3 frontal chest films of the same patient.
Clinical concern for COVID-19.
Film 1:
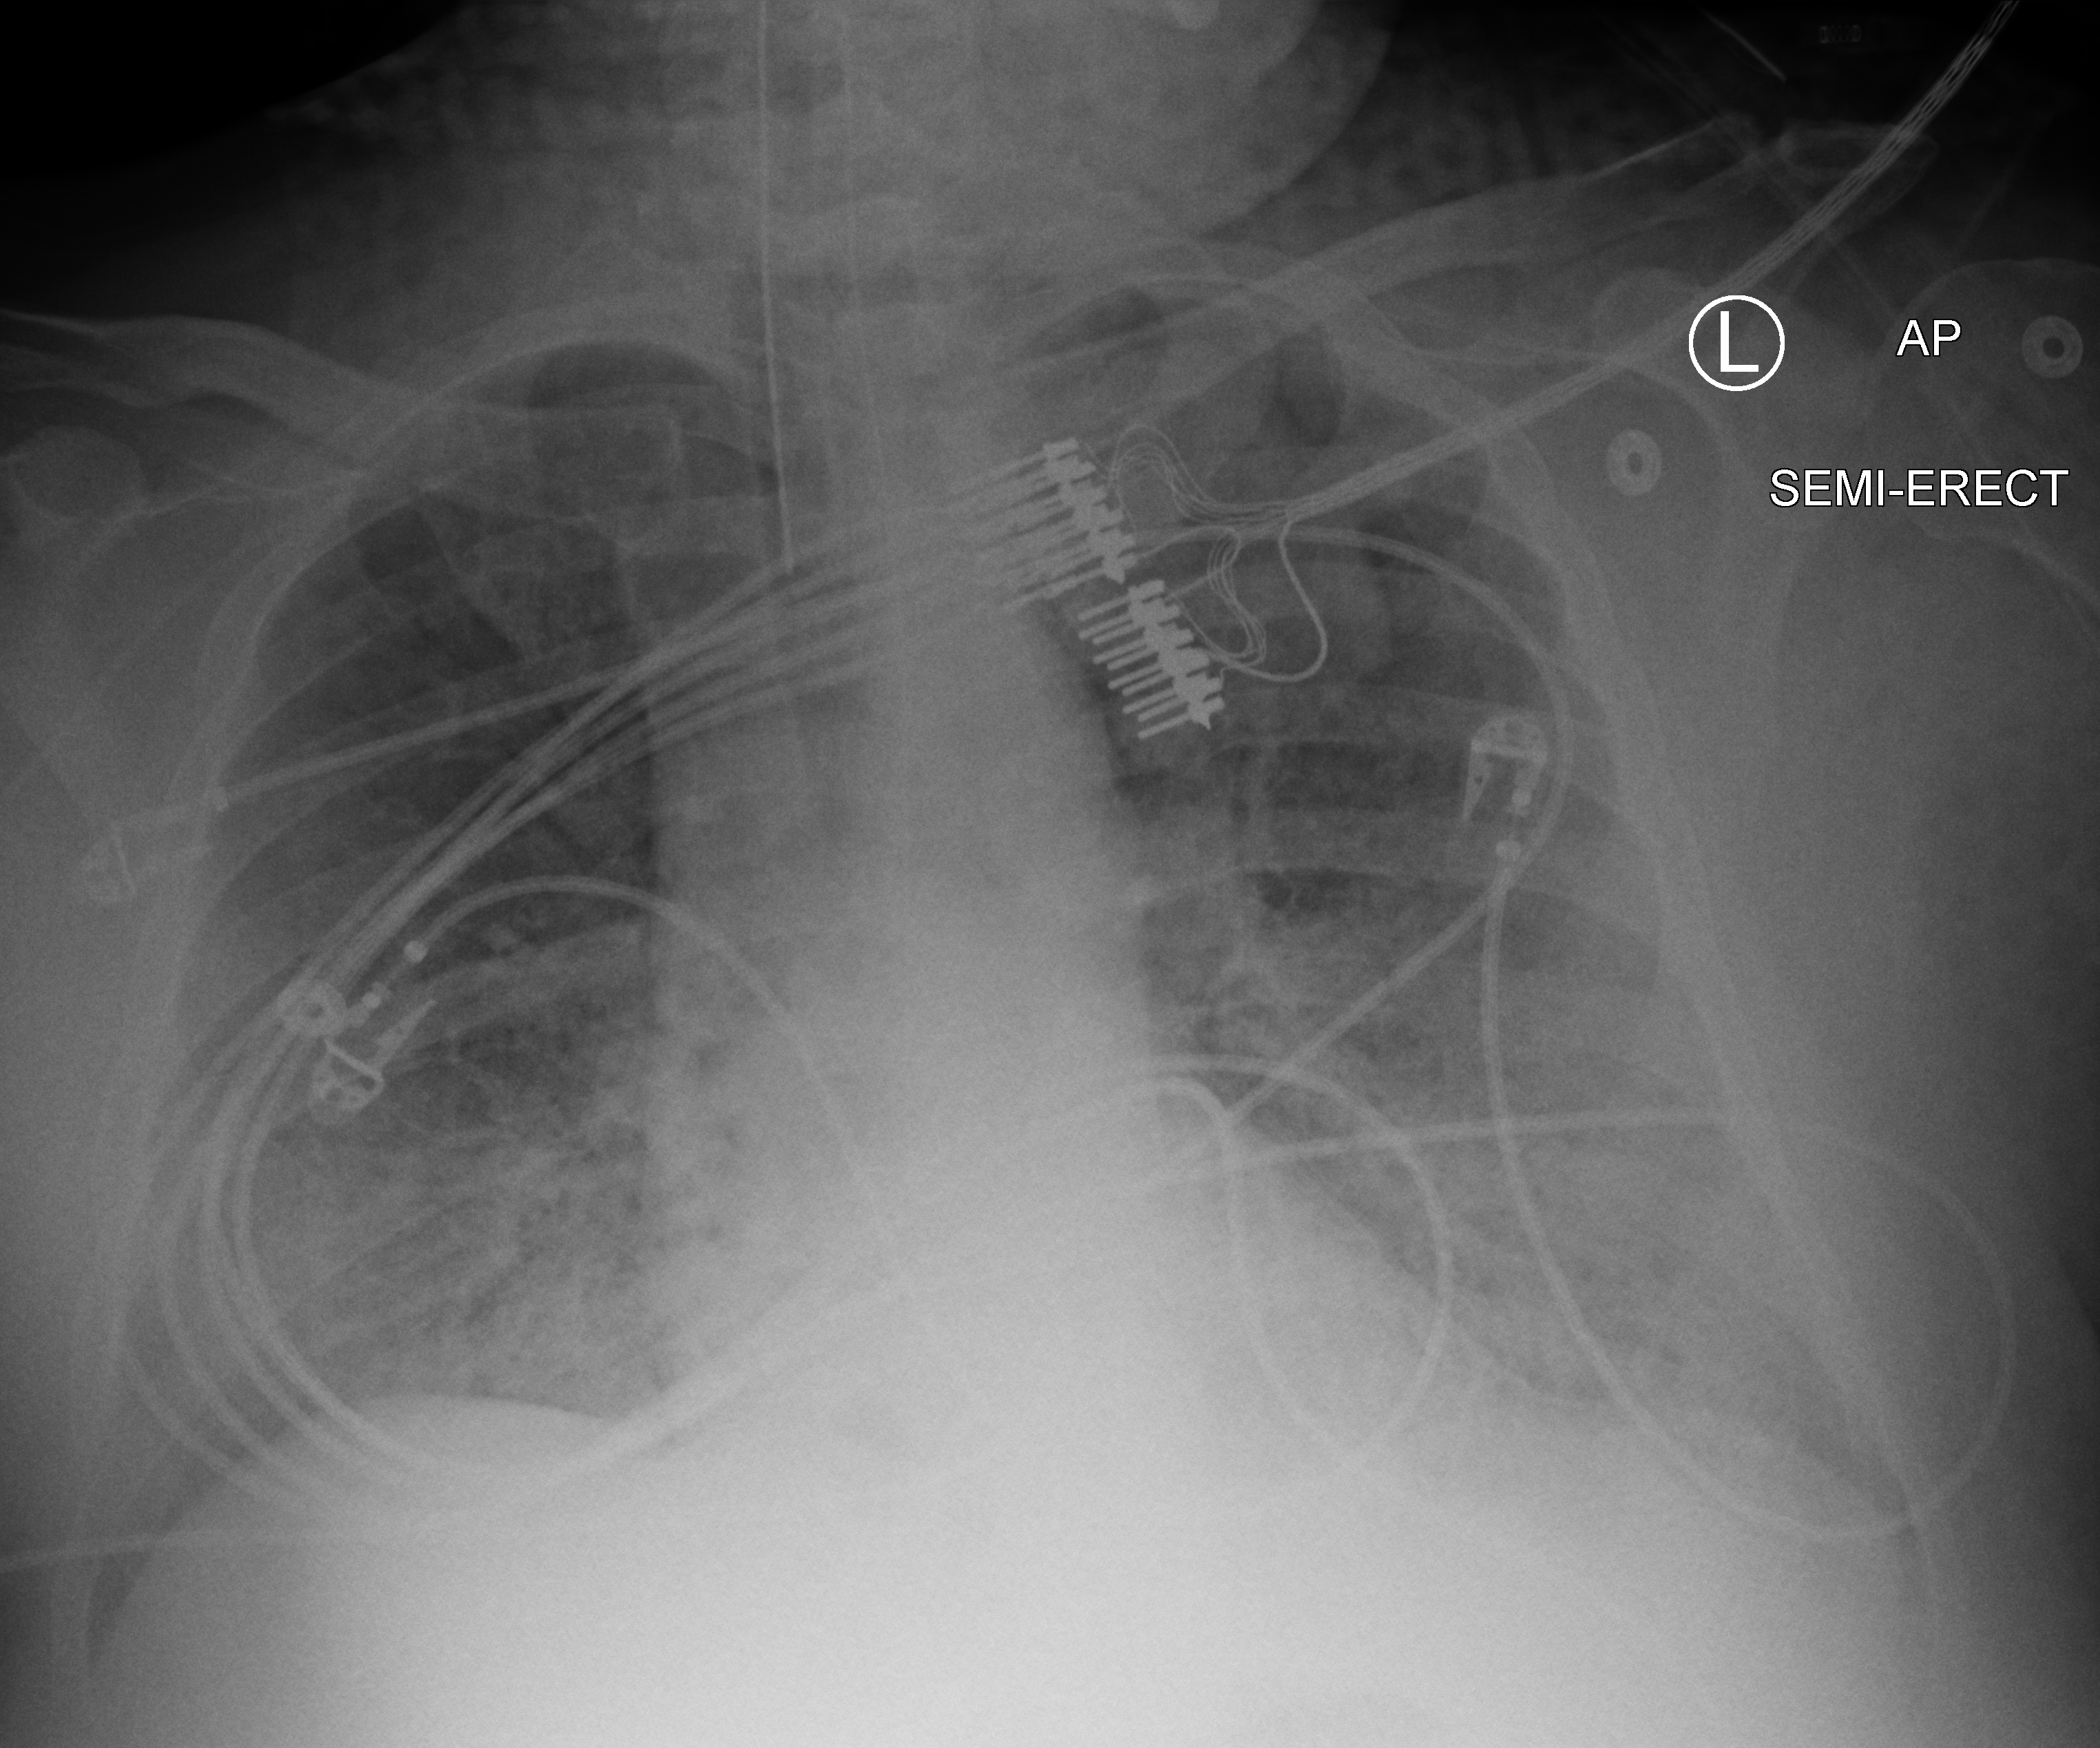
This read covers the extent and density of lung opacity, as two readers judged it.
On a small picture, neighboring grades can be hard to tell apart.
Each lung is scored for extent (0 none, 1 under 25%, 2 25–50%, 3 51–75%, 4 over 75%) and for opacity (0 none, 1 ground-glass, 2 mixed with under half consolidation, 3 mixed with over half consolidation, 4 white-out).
Reader 1: extent right 4, left 4 (total 8); opacity right 3, left 4 (total 7).
Reader 2: extent right 4, left 4 (total 8); opacity right 3, left 3 (total 6).
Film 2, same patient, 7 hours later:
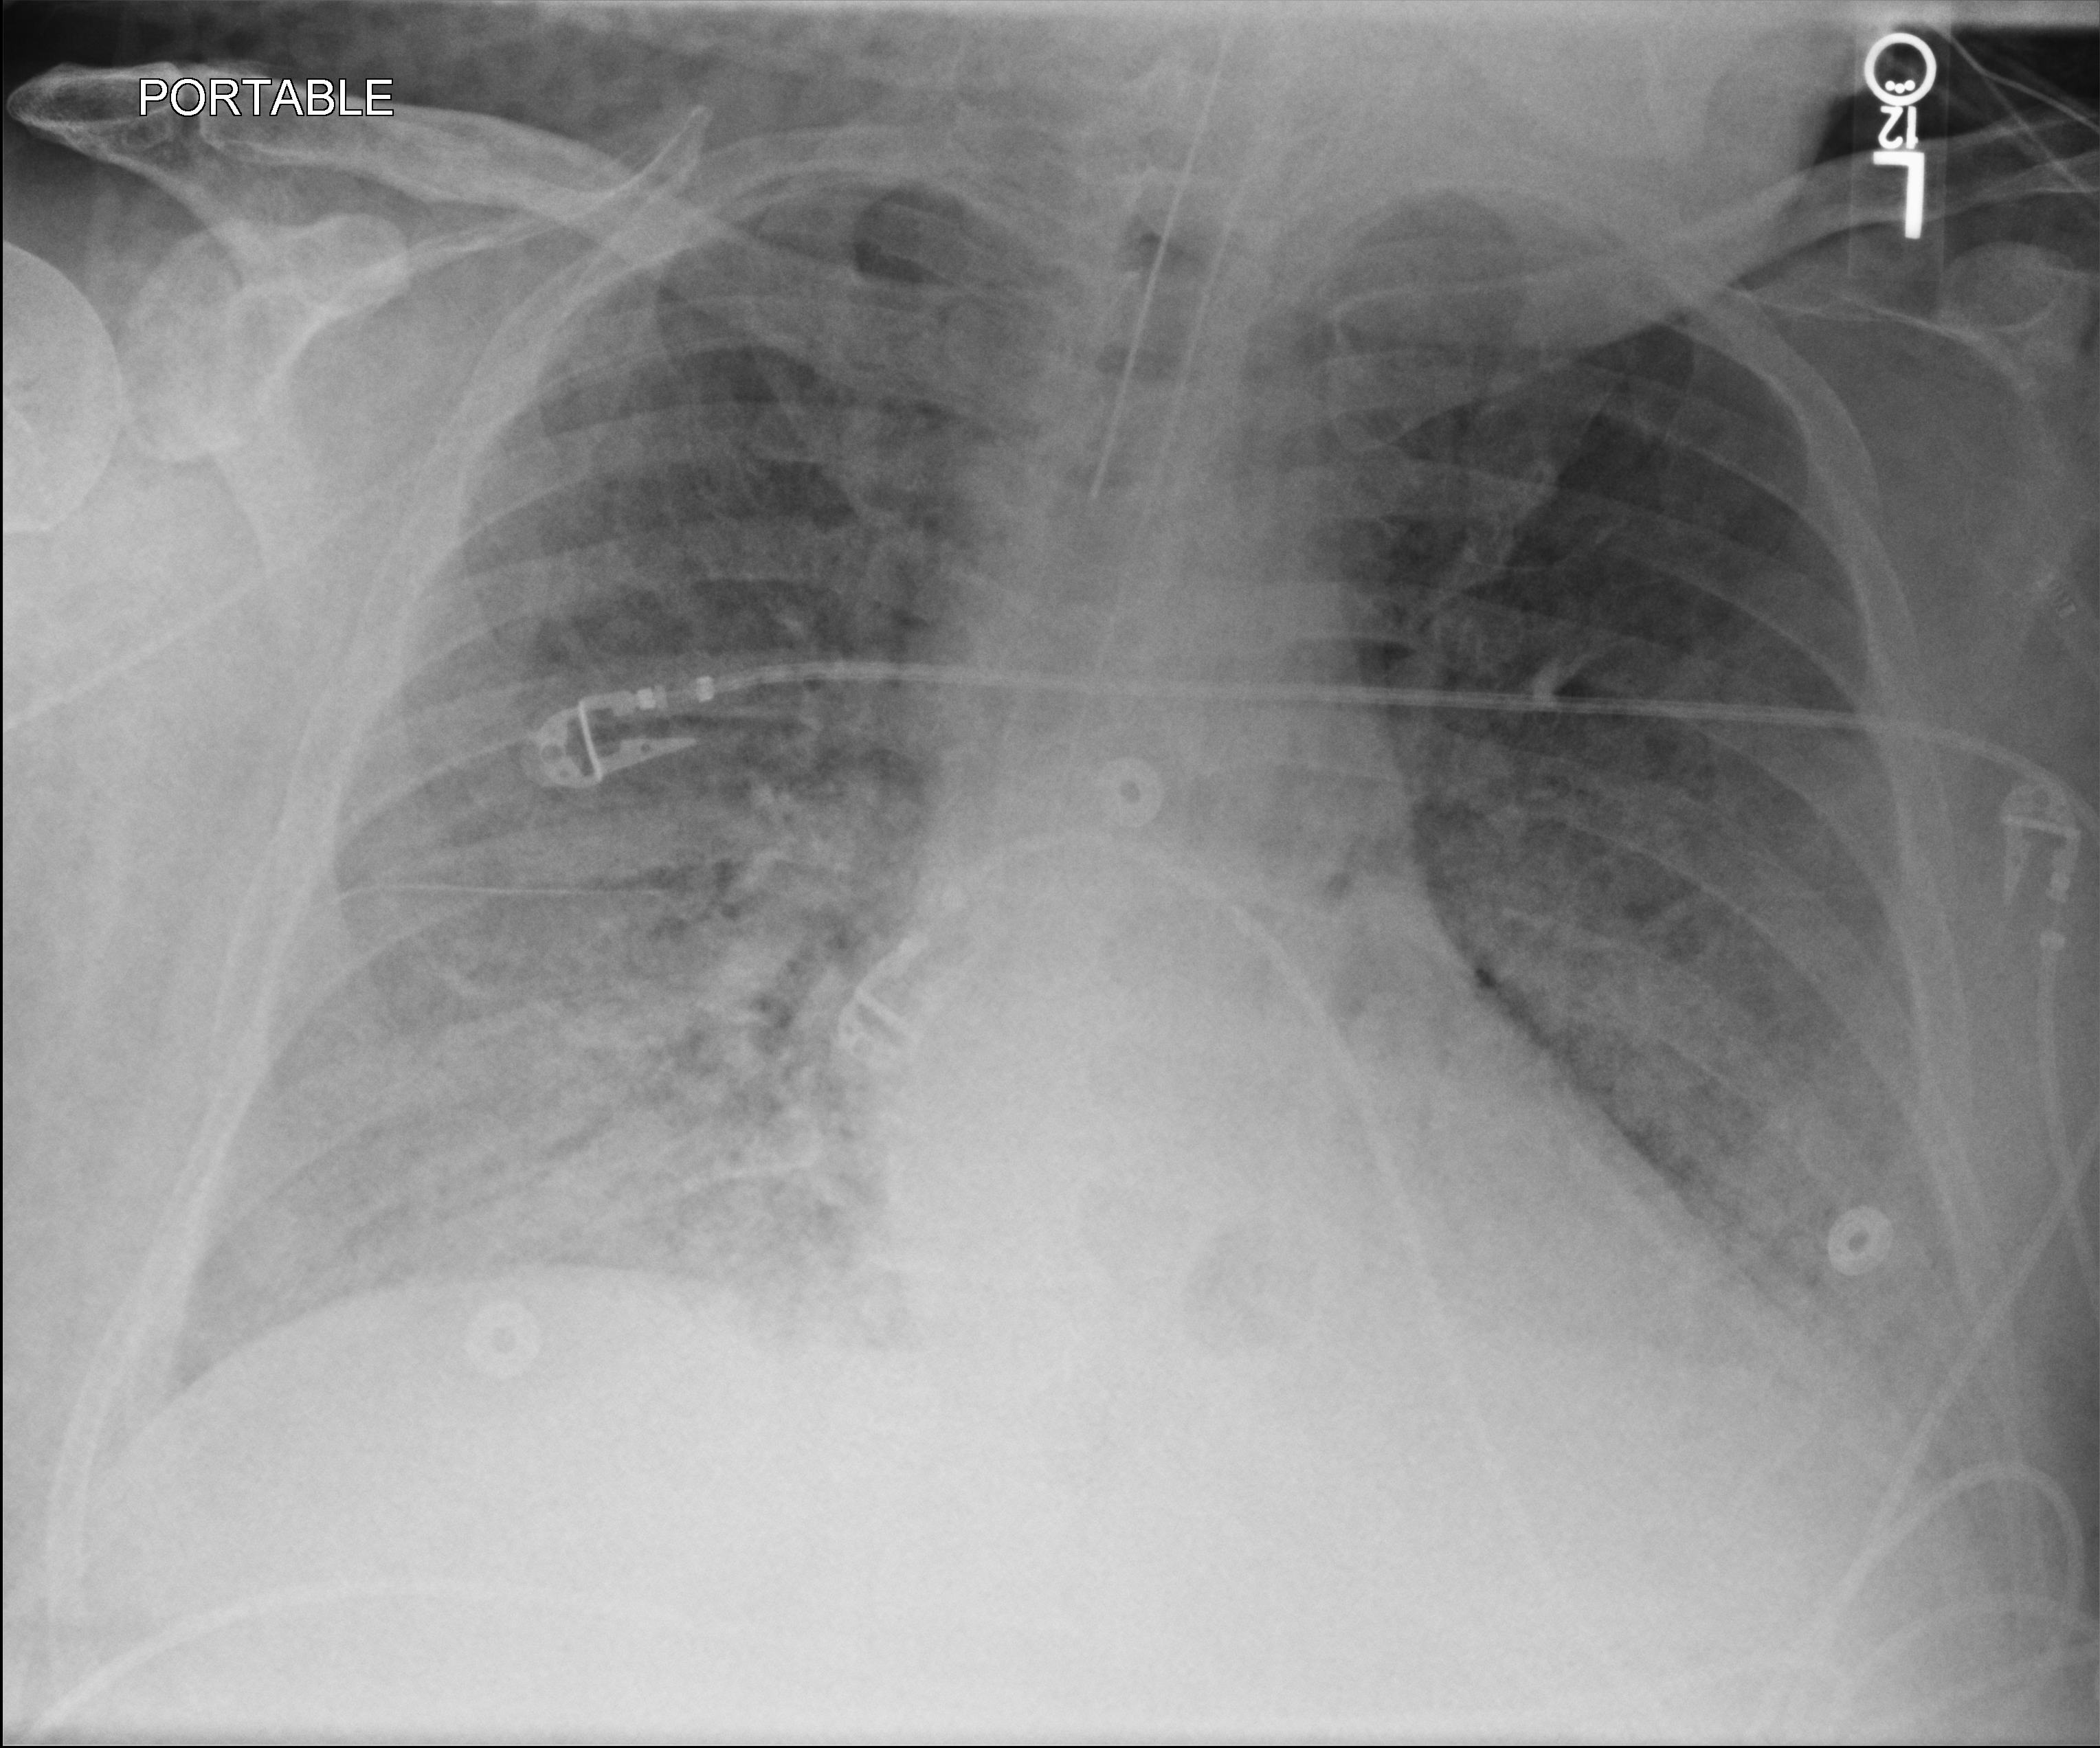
Reader 1: extent right 4, left 3 (total 7); opacity right 4, left 3 (total 7).
Reader 2: extent right 4, left 4 (total 8); opacity right 3, left 3 (total 6).
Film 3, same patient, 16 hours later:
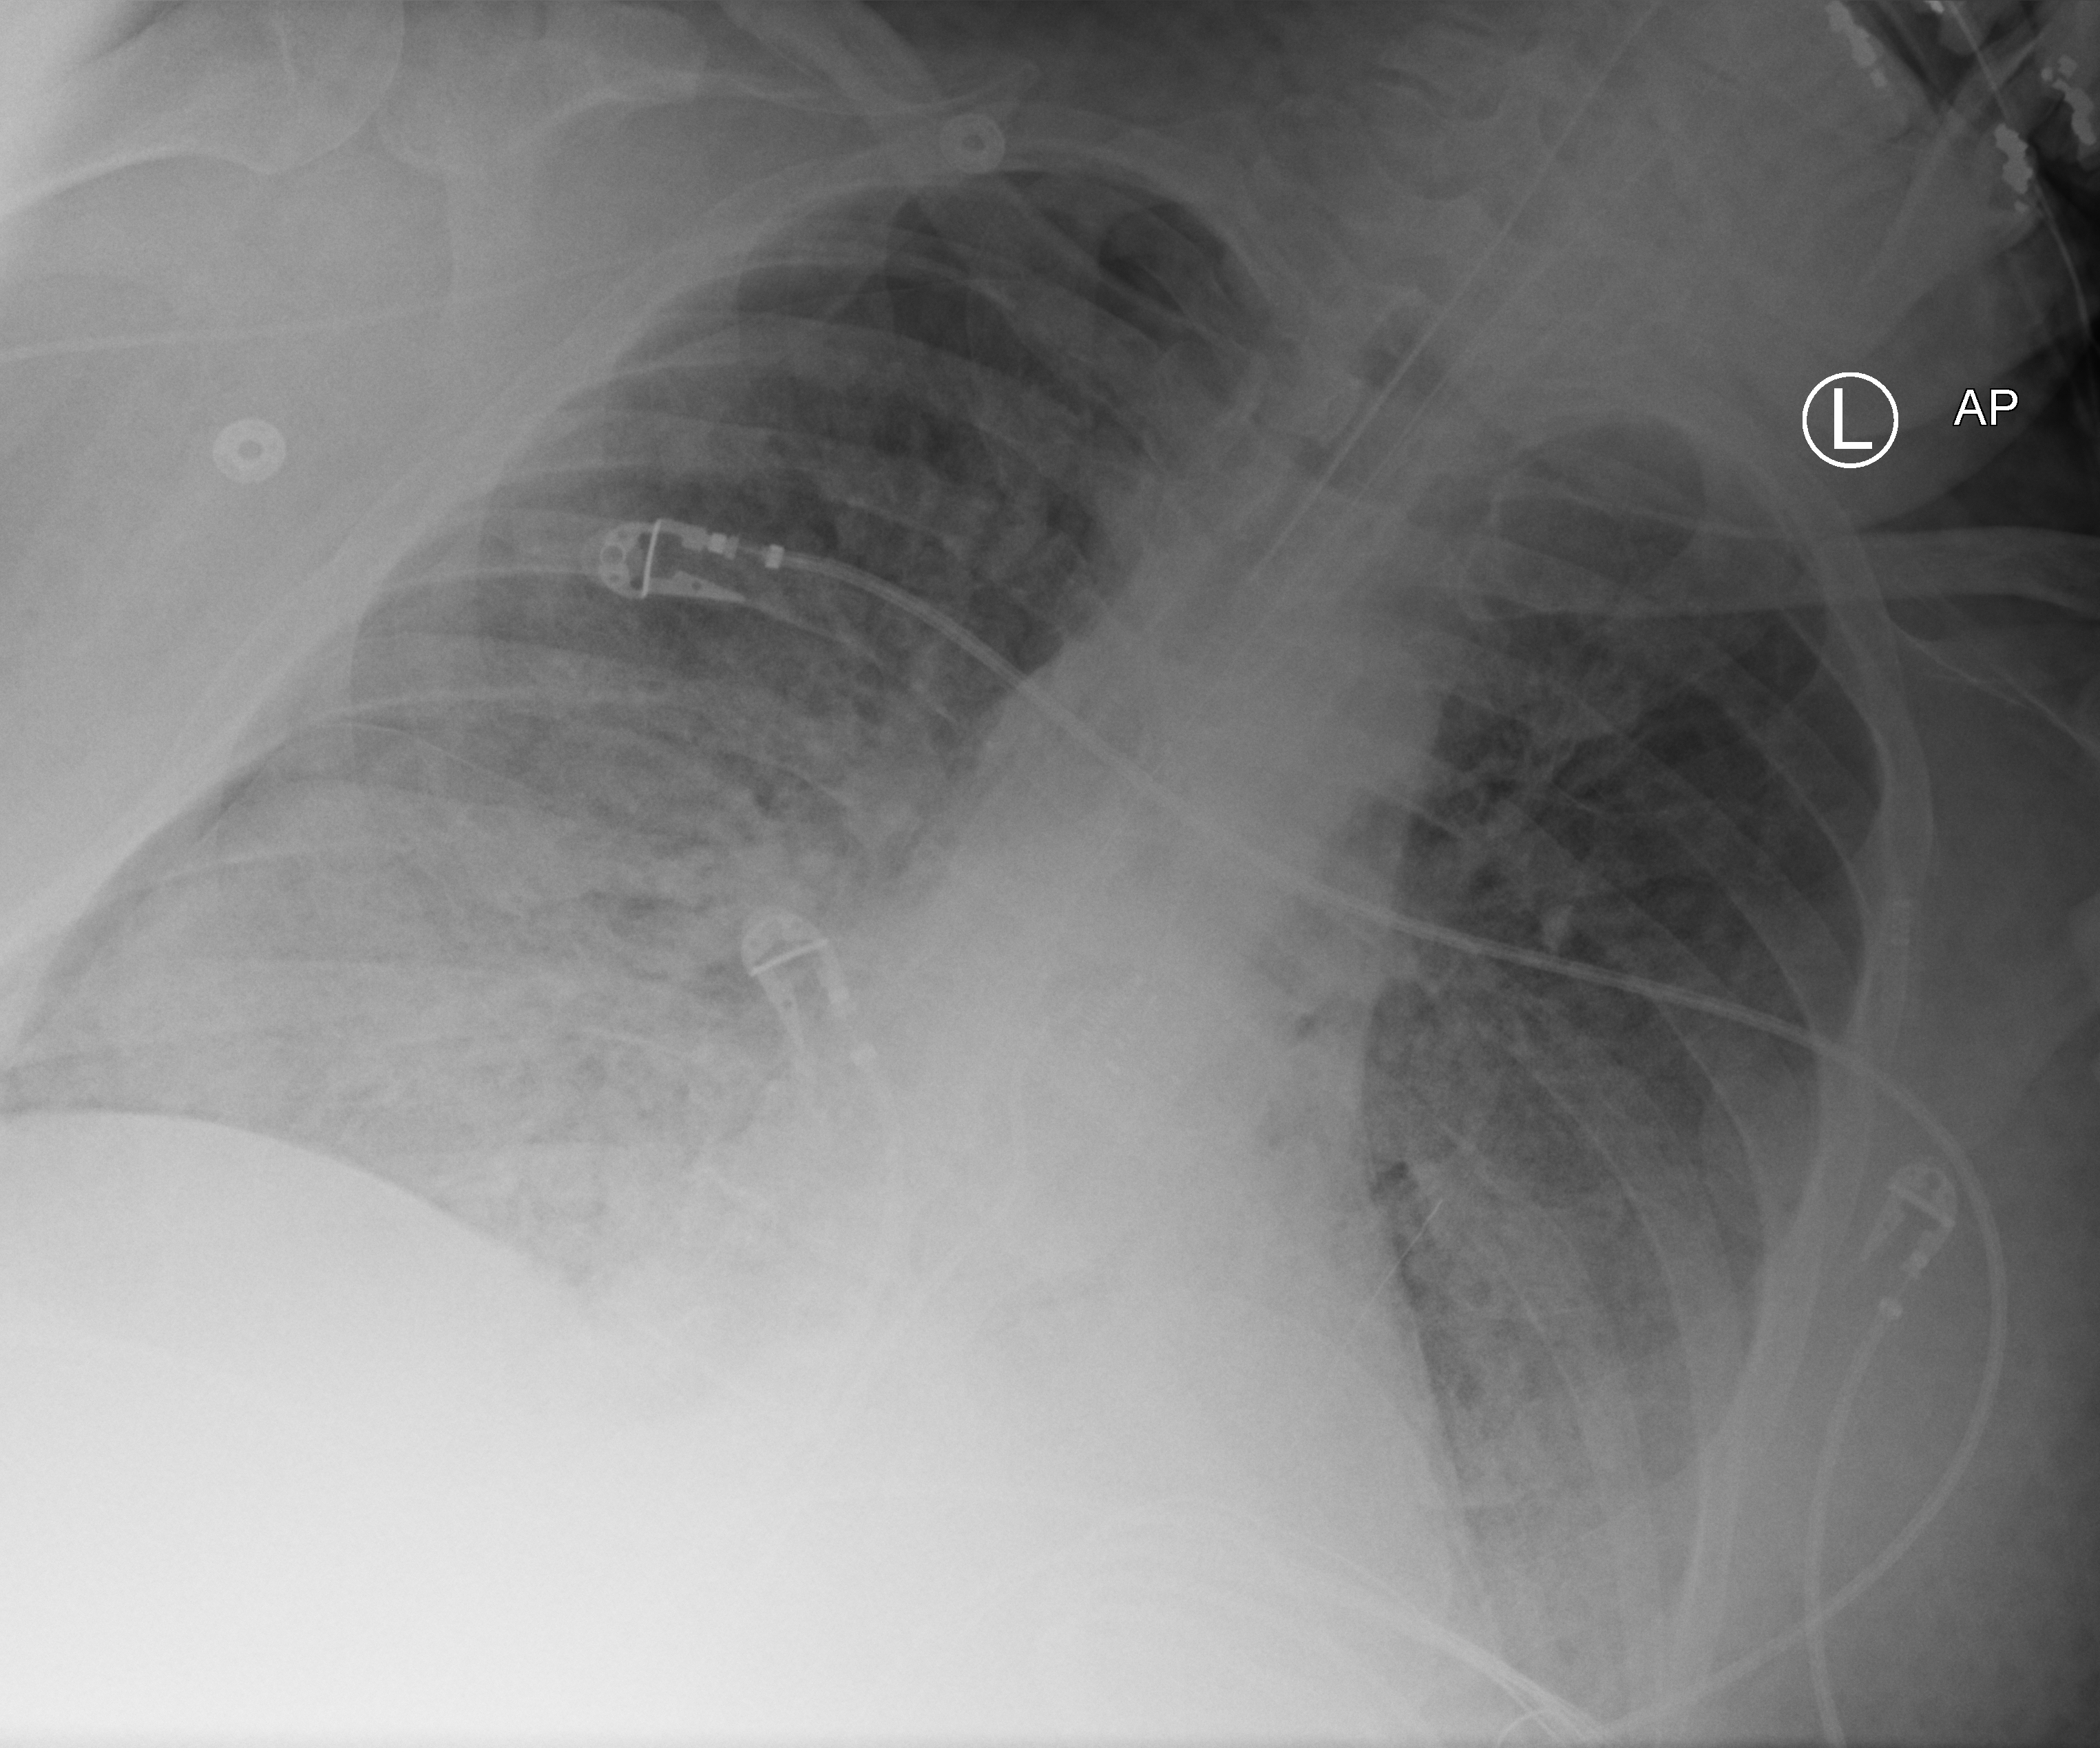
Reader 1: extent right 4, left 4 (total 8); opacity right 4, left 3 (total 7).
Reader 2: extent right 4, left 3 (total 7); opacity right 3, left 3 (total 6).
Mean total extent fell from 8 of 8 on the first film to 7.5 on the last.